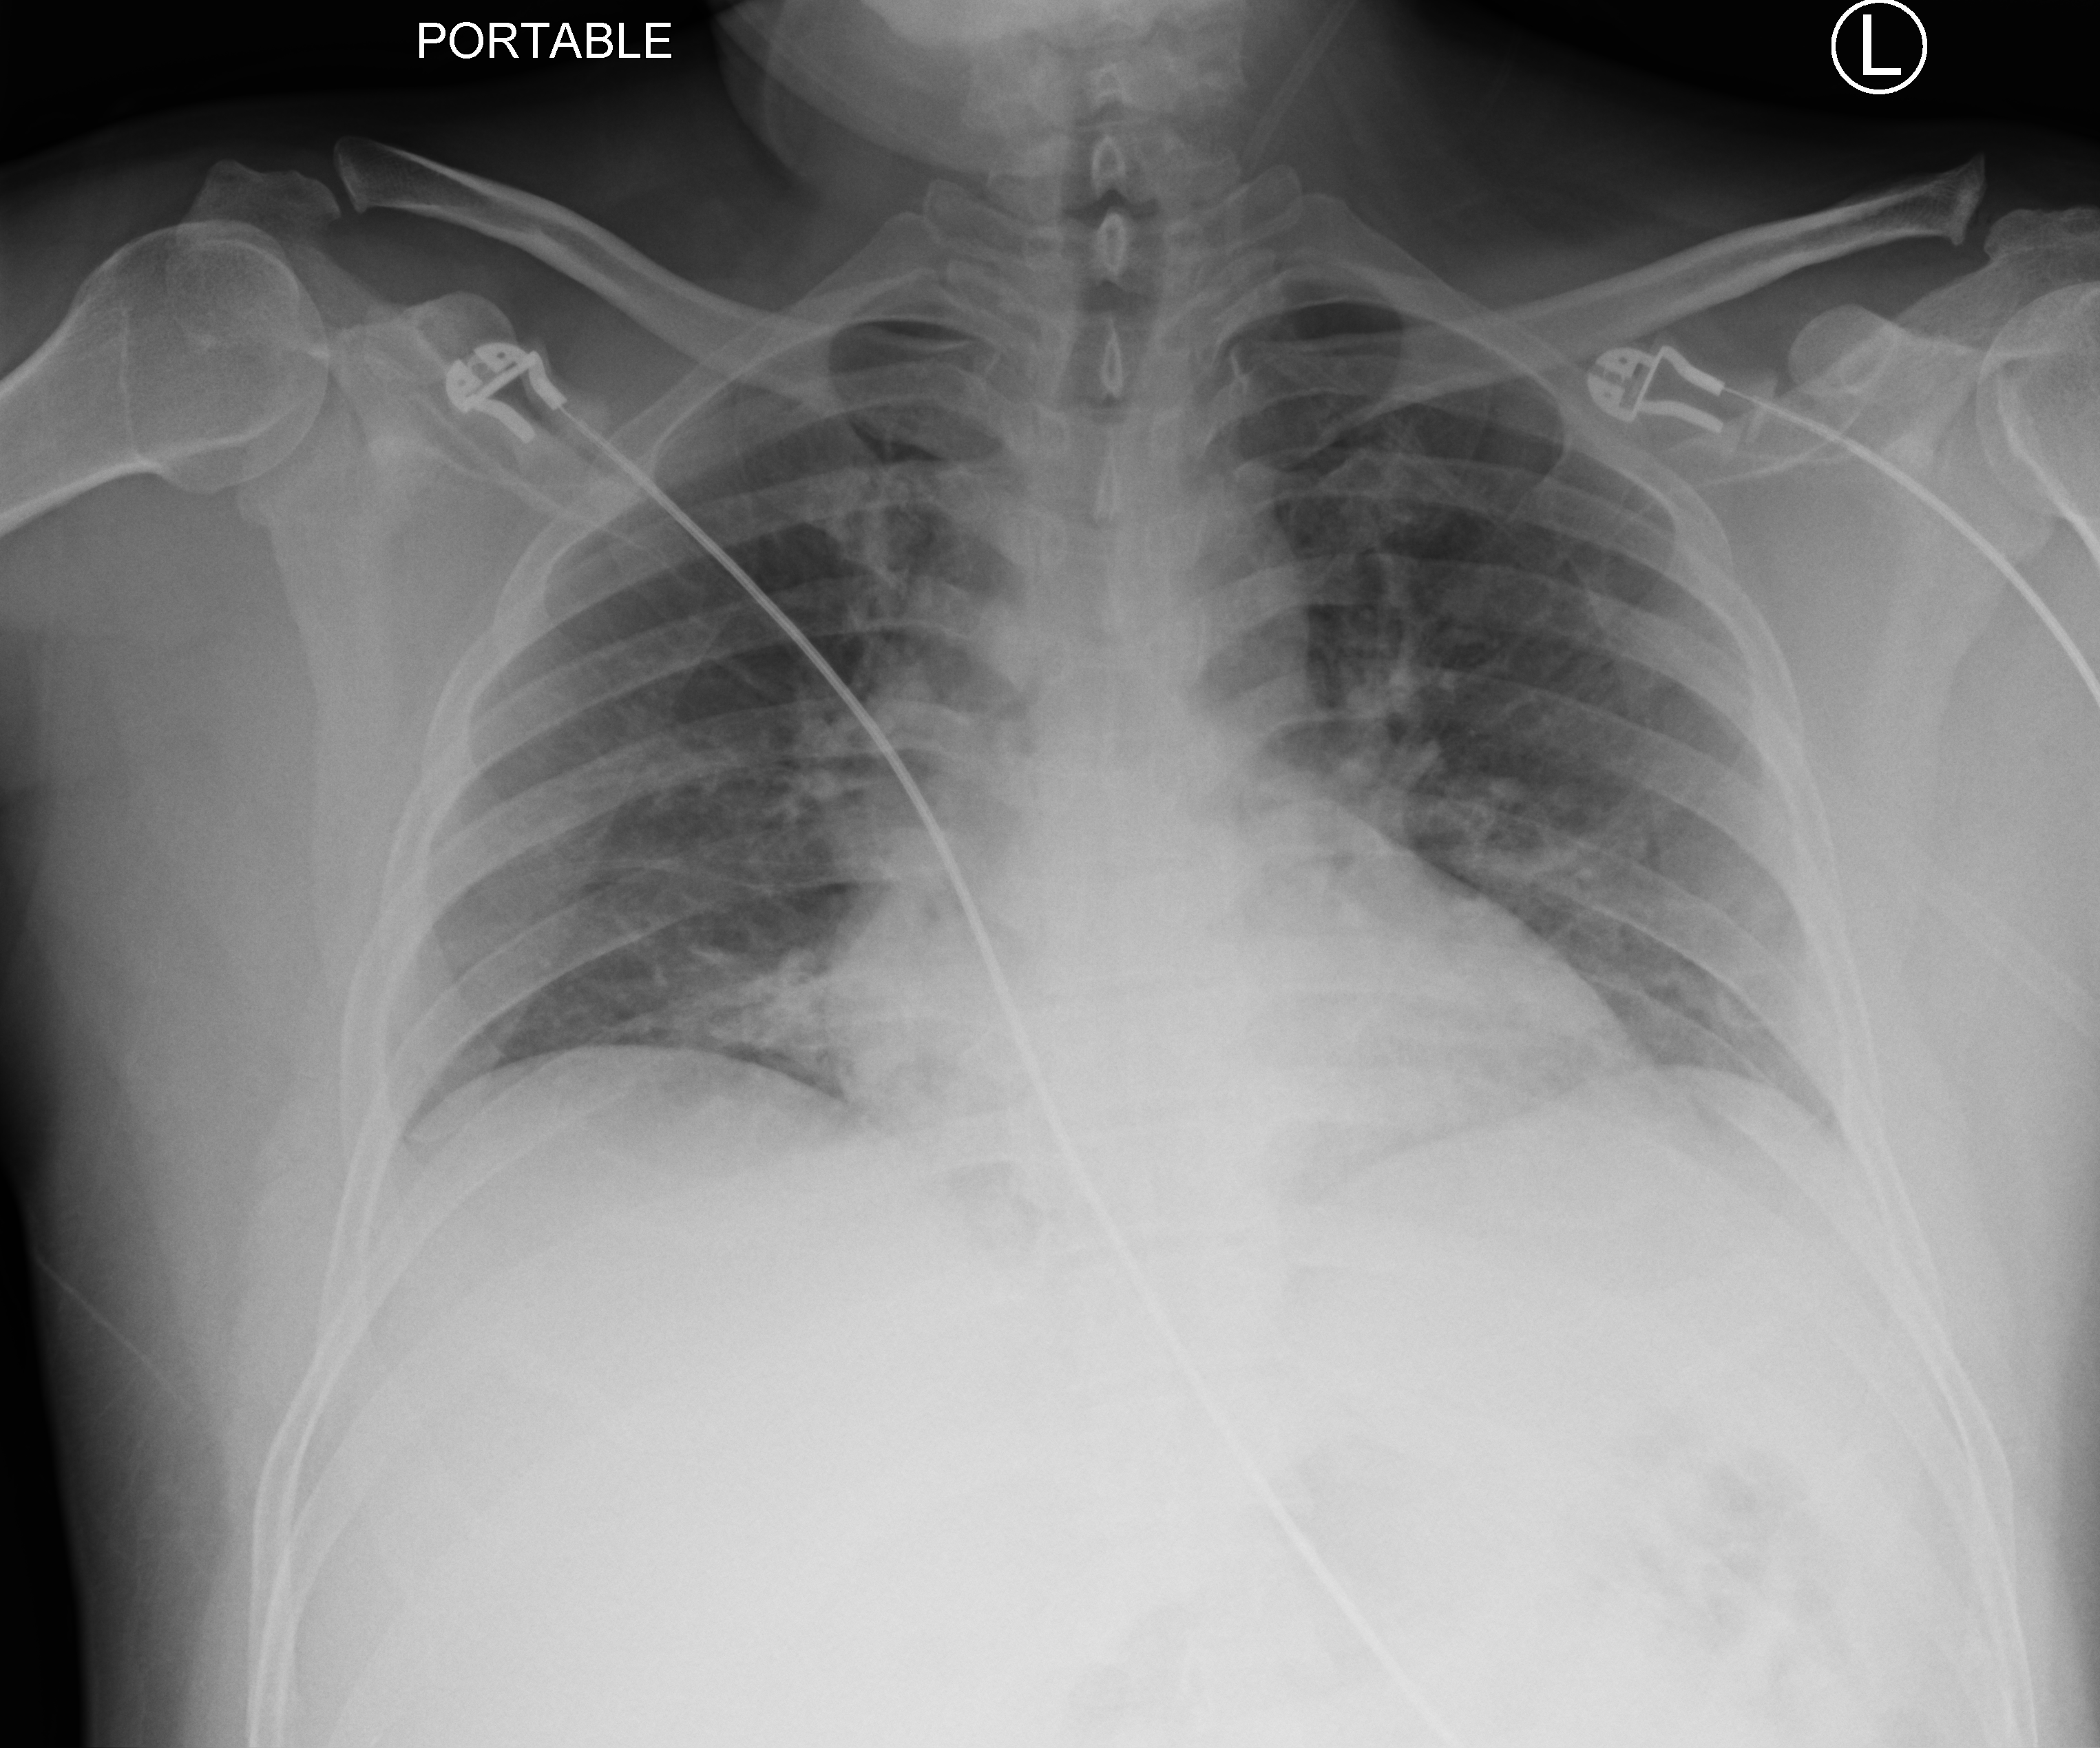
Frontal chest radiograph.
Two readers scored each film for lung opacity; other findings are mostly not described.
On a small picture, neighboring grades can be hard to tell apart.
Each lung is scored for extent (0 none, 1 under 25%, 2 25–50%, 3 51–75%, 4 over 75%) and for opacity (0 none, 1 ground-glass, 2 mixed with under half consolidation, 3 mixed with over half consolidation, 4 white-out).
Reader 1: extent right 1, left 1 (total 2); opacity right 2, left 2 (total 4).
Reader 2: extent right 1, left 1 (total 2); opacity right 2, left 1 (total 3).